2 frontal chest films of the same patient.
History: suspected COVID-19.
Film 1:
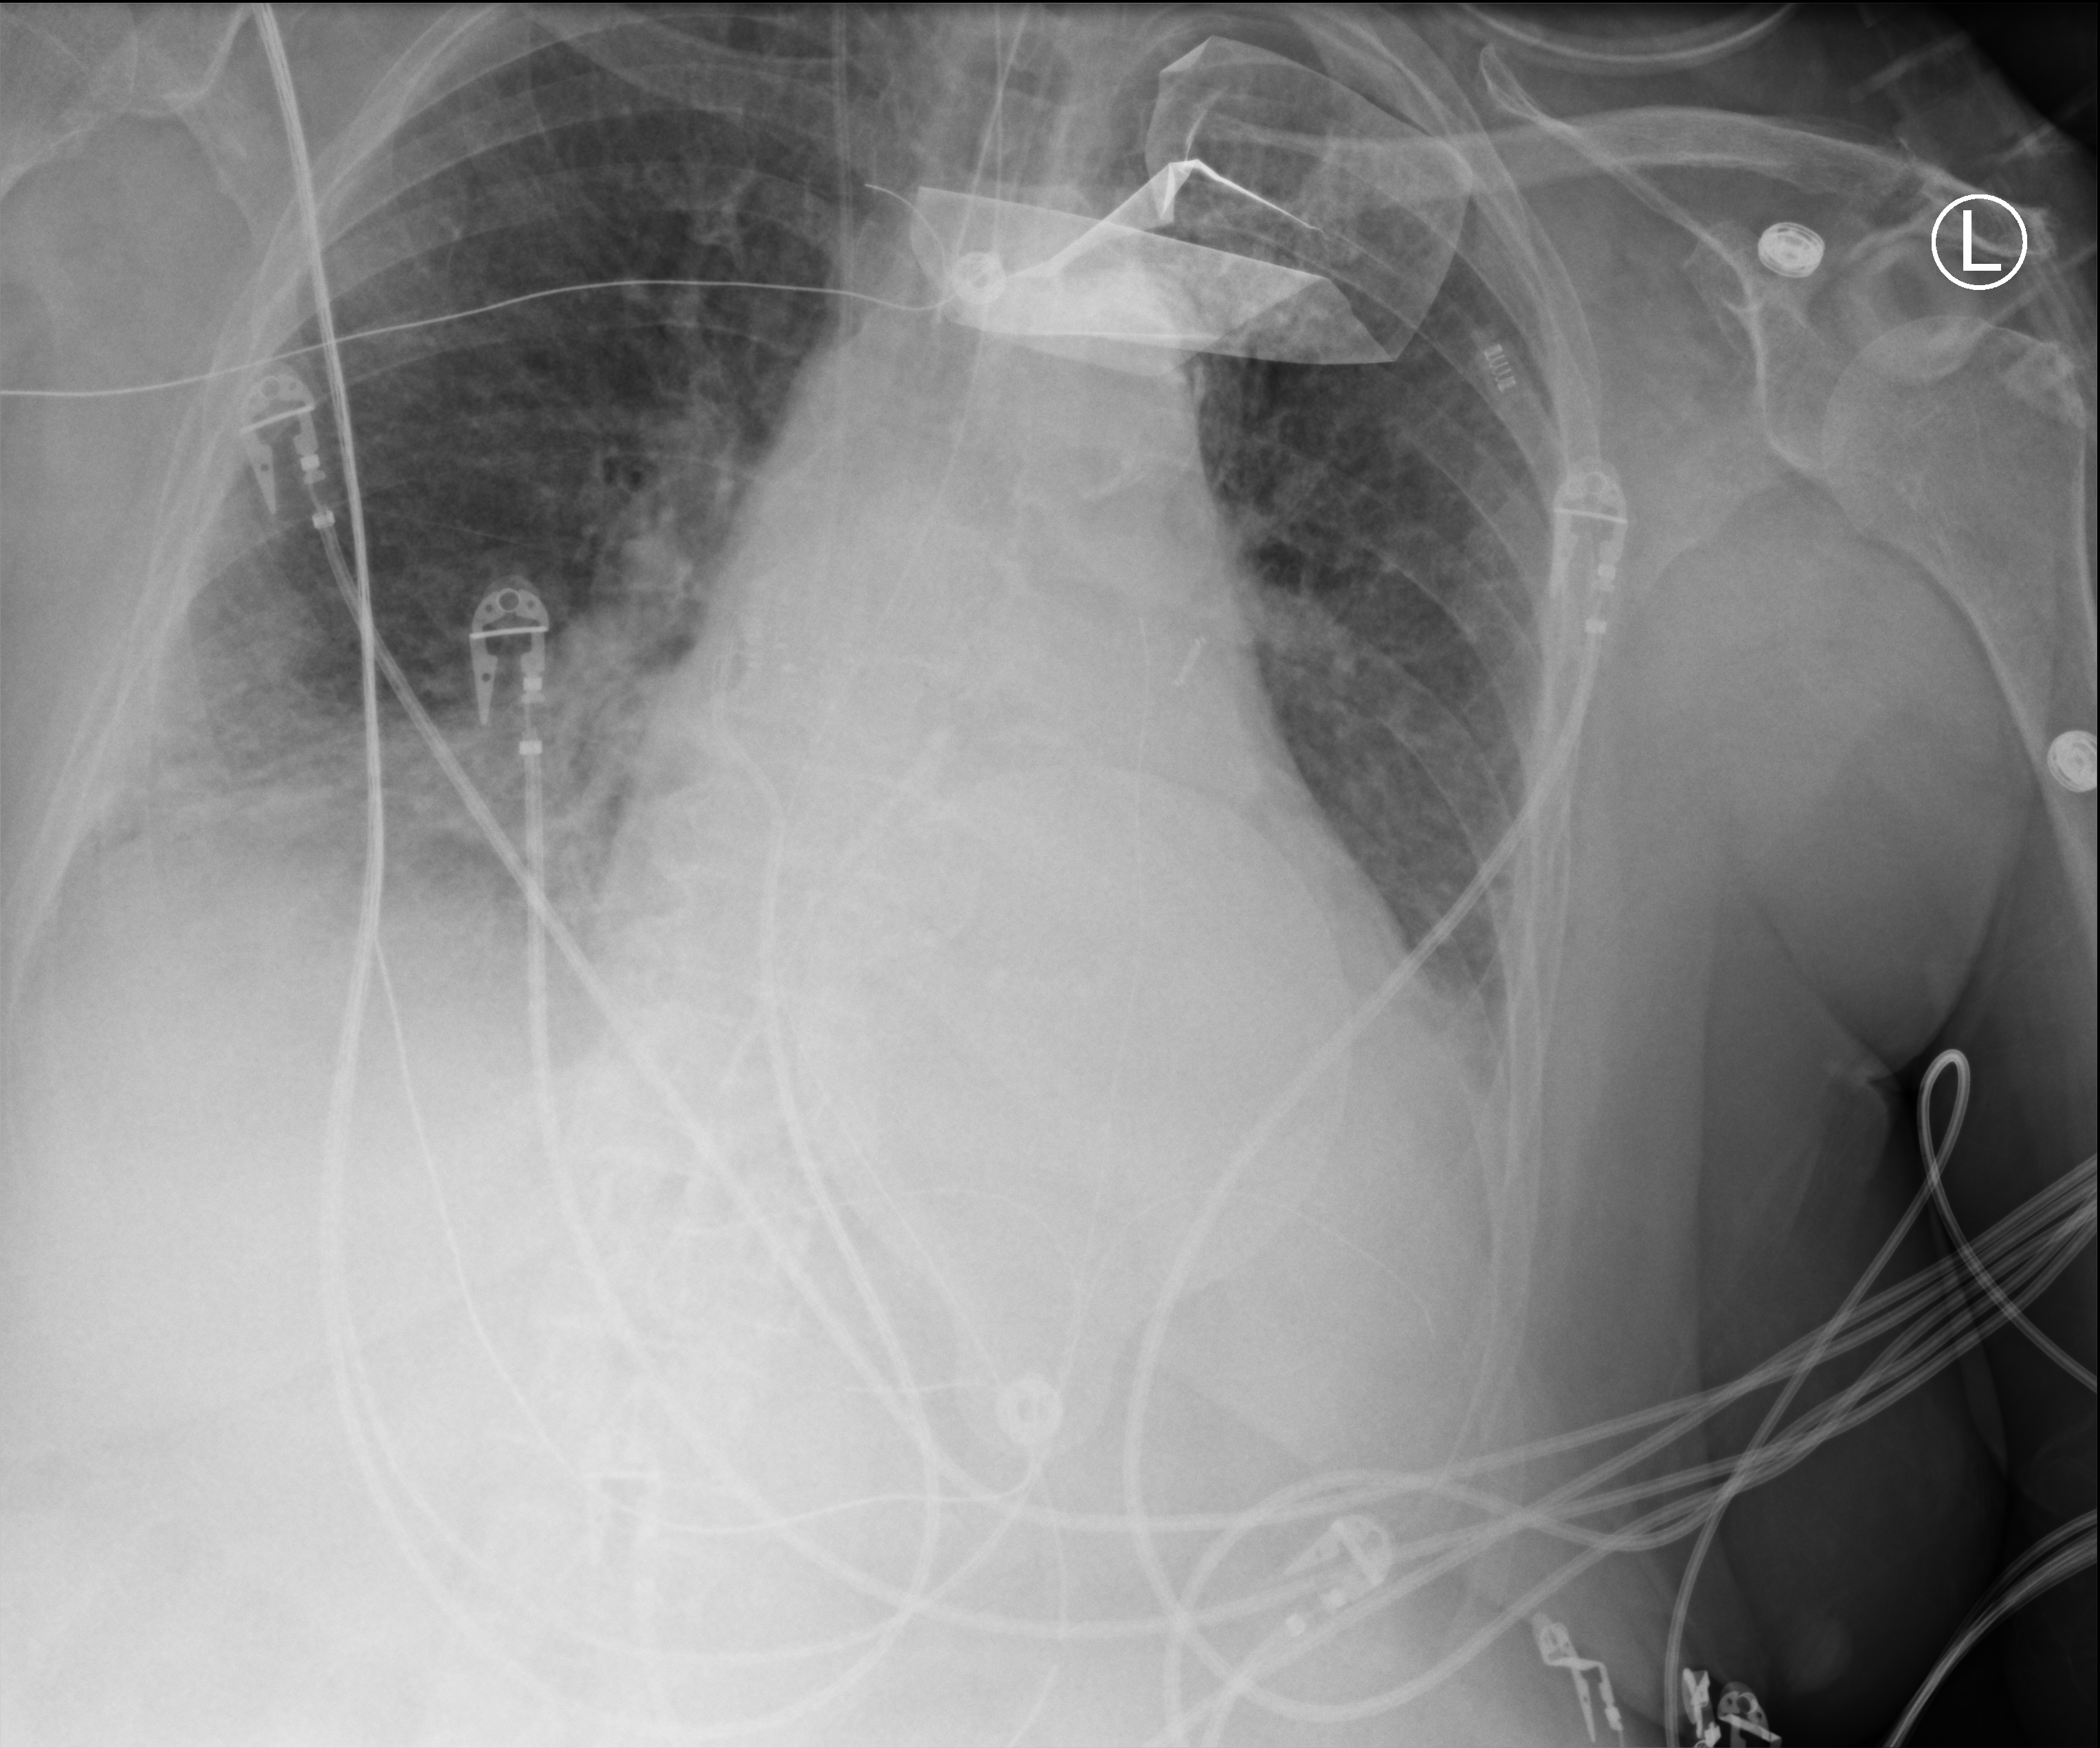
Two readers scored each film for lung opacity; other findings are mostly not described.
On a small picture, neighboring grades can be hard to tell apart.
Right lung: mixed opacity, mostly ground-glass, involving under 25%. Left lung: ground-glass opacity, involving under 25%.
Note: possible atelectasis or effusions.
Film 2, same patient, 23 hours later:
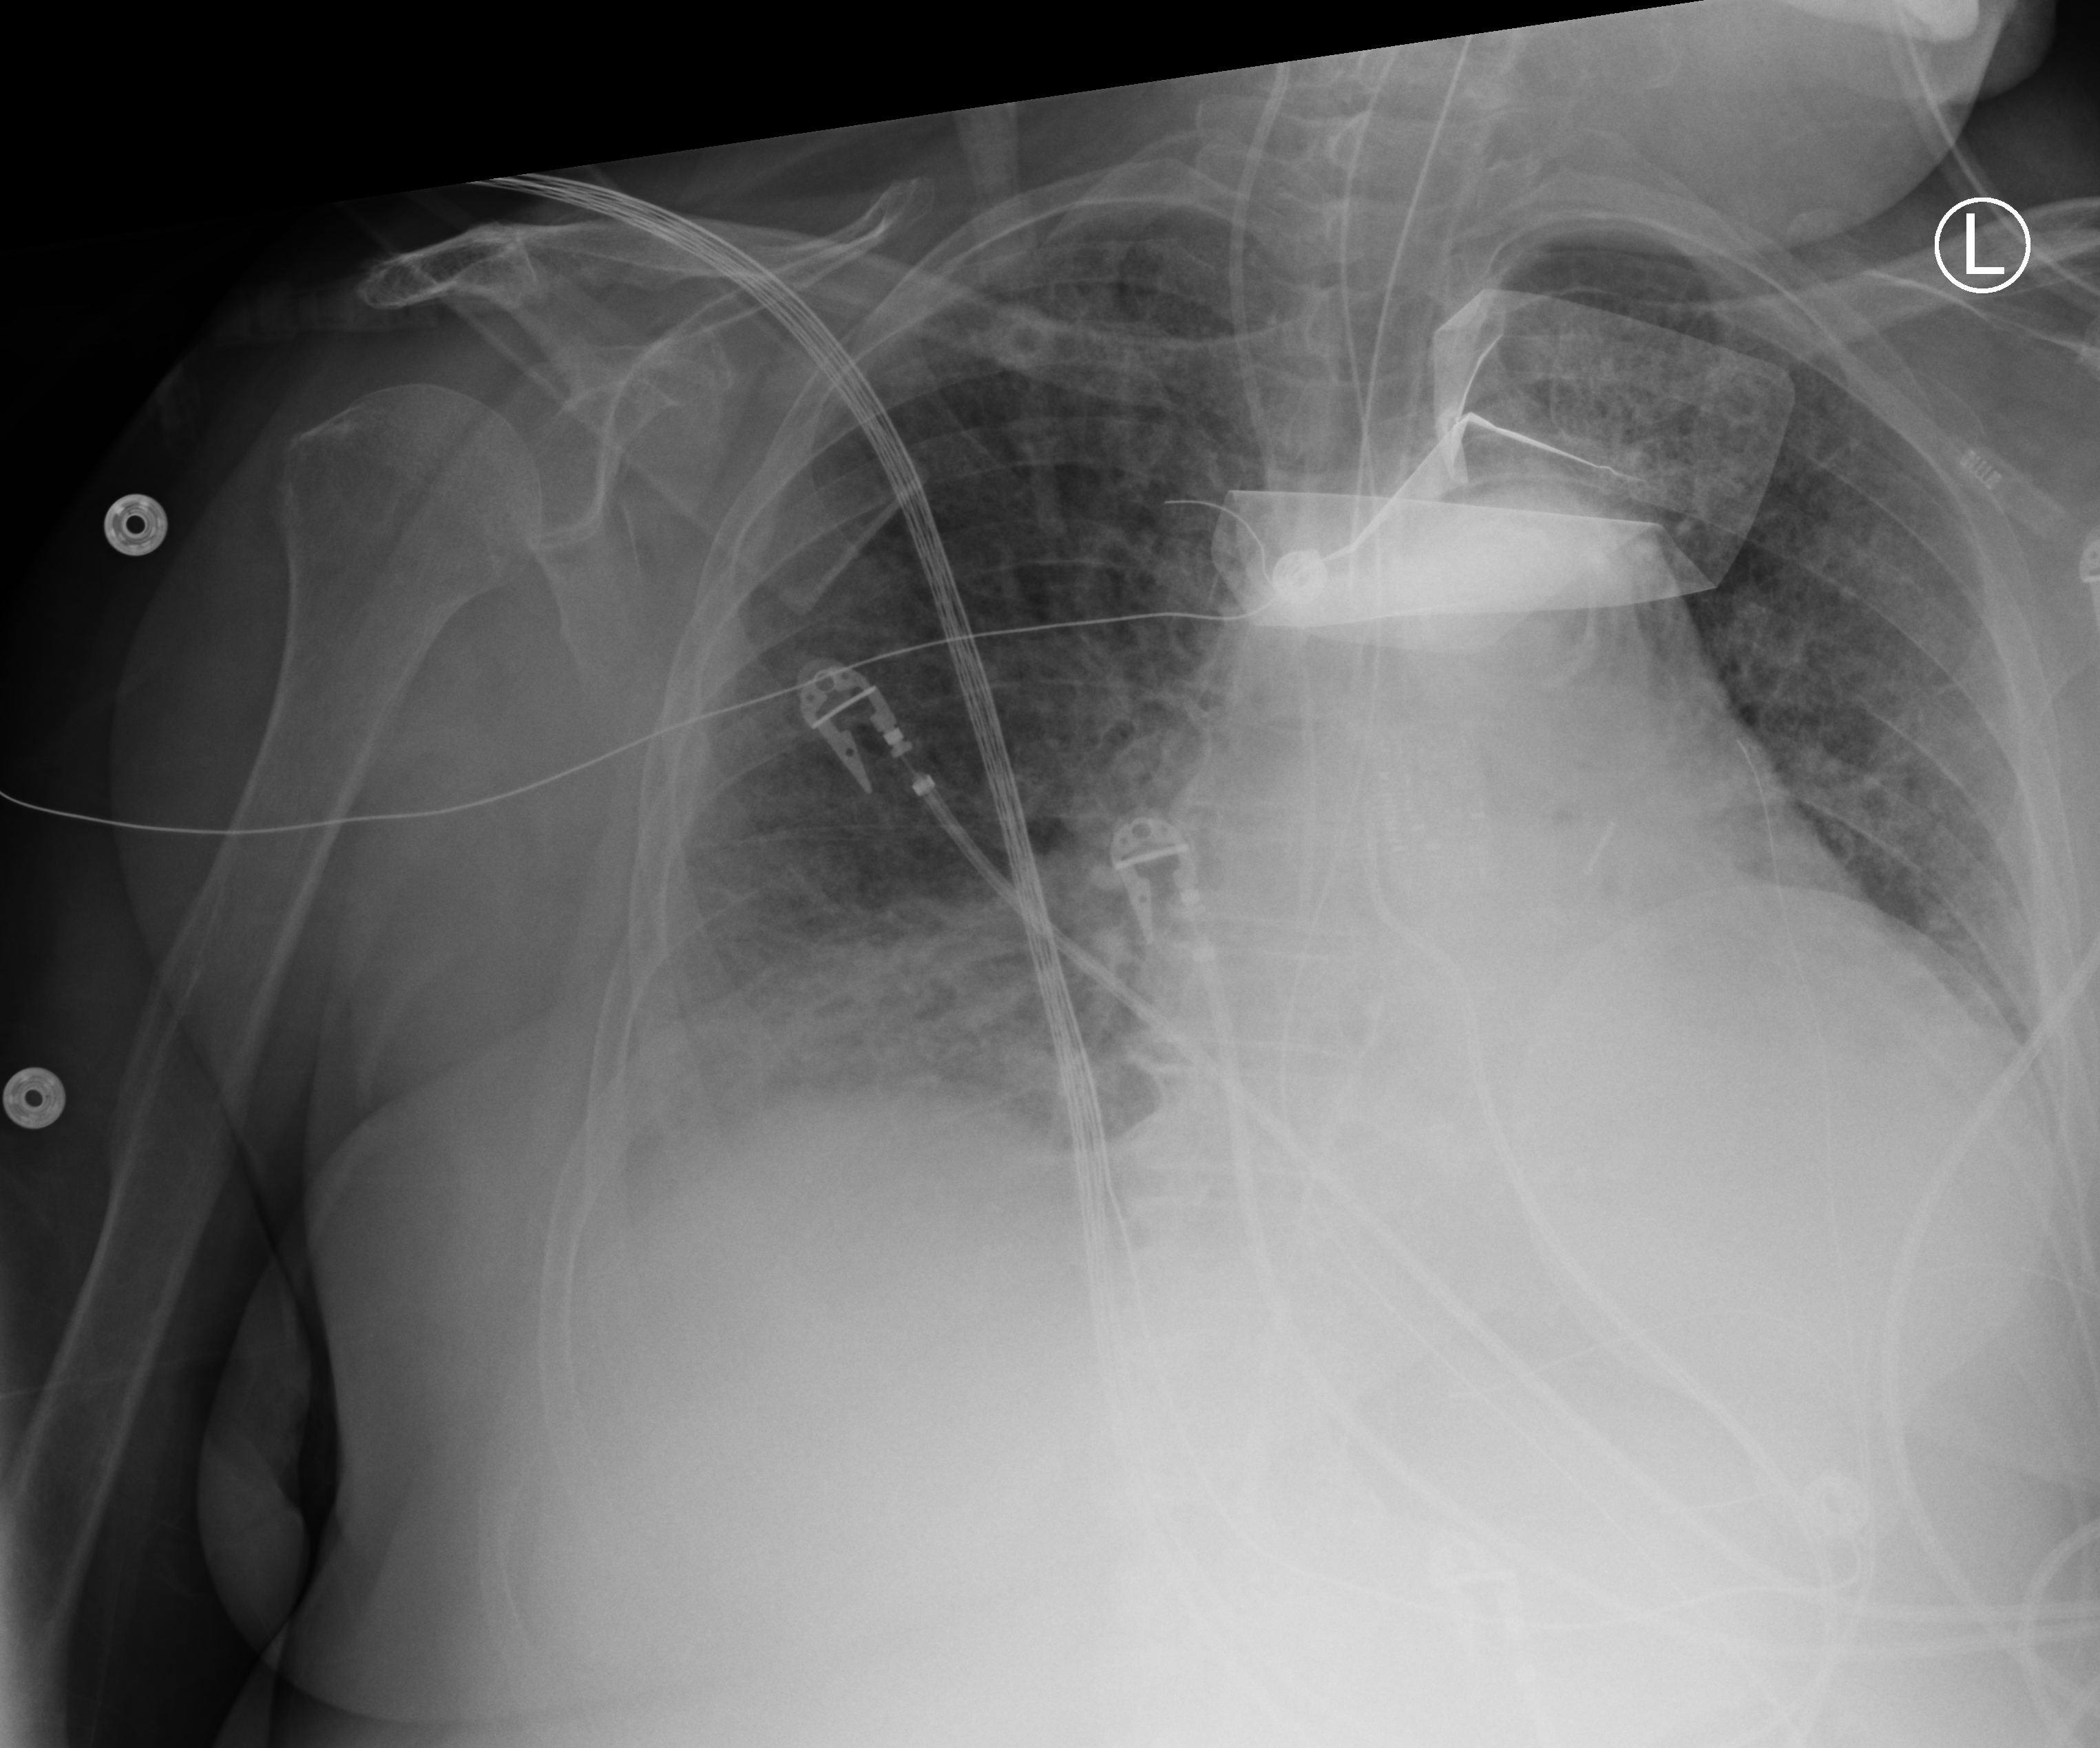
Right lung: mixed opacity, mostly ground-glass, involving up to 50% (readers differ). Left lung: one reader saw ground-glass opacity, involving 25–50%; the other saw mixed opacity, mostly ground-glass, involving 25–50%.
Note: pacer pads limit evaluation of the left lung.
Mean total extent rose from 2 of 8 on the first film to 3.5 on the last.